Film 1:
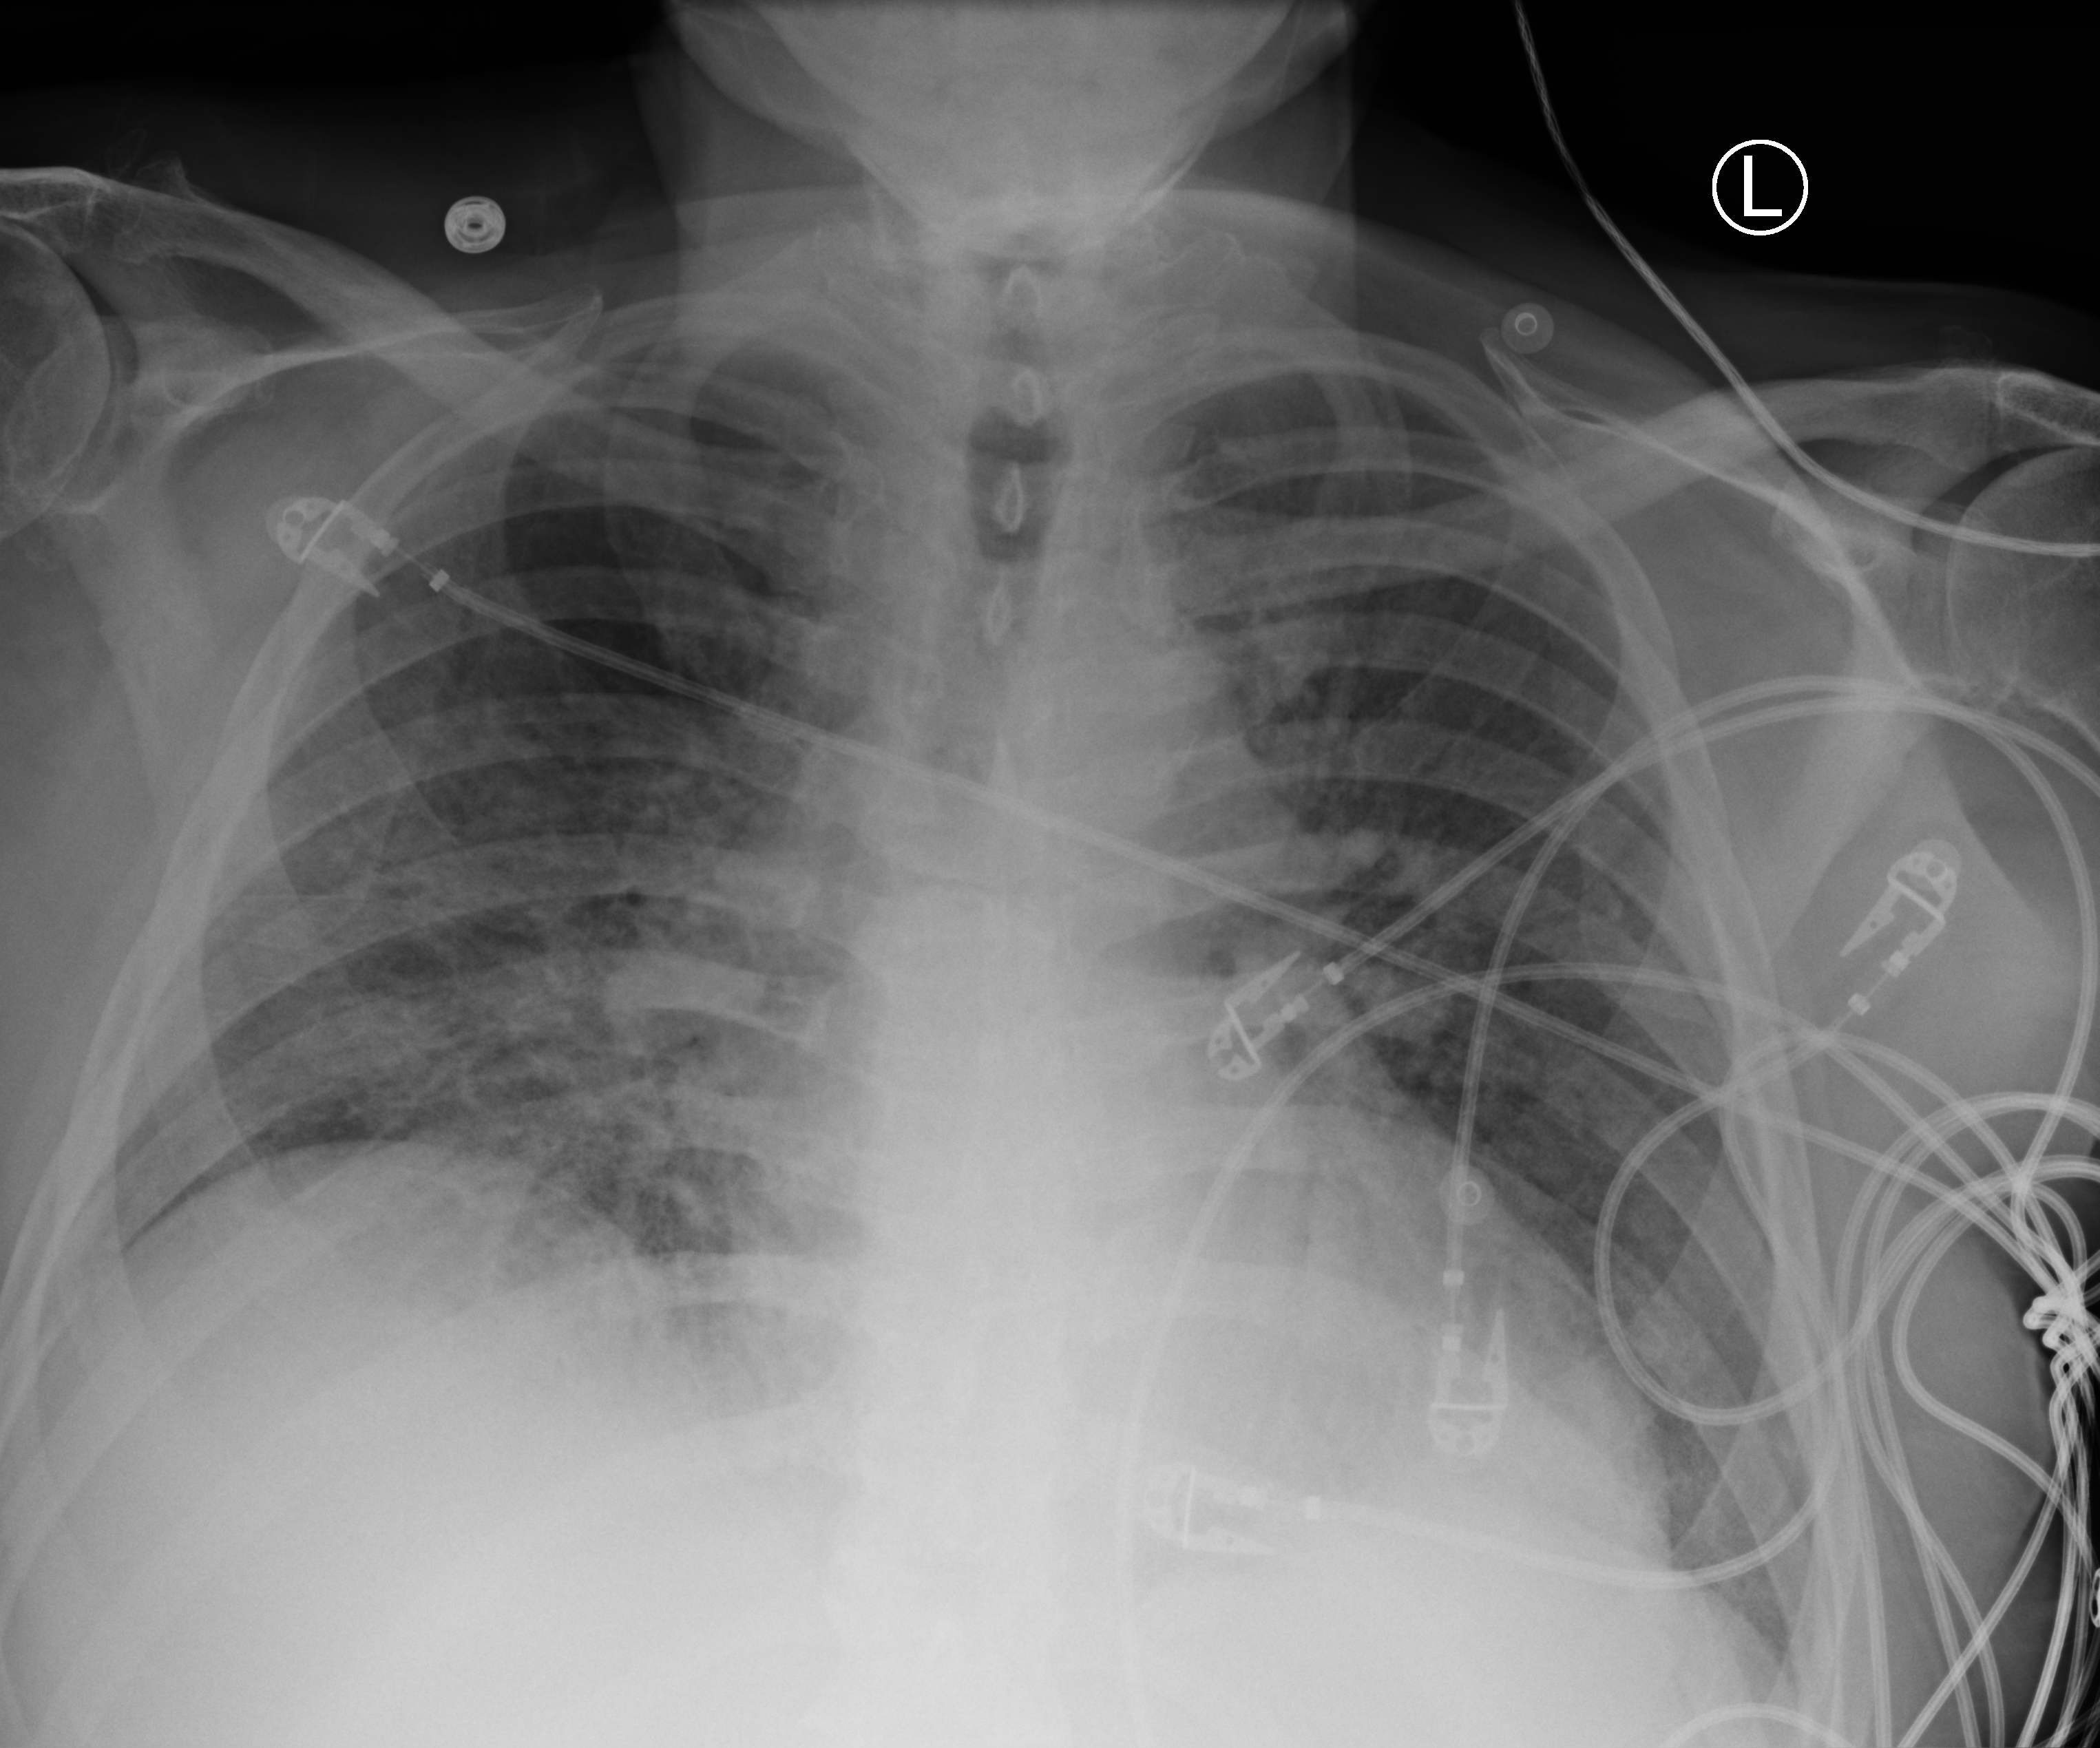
Frontal chest radiograph.
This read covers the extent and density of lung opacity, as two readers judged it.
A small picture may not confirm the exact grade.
Right lung: ground-glass opacity, involving 25–75% (readers differ). Left lung: ground-glass opacity, involving up to 50% (readers differ).
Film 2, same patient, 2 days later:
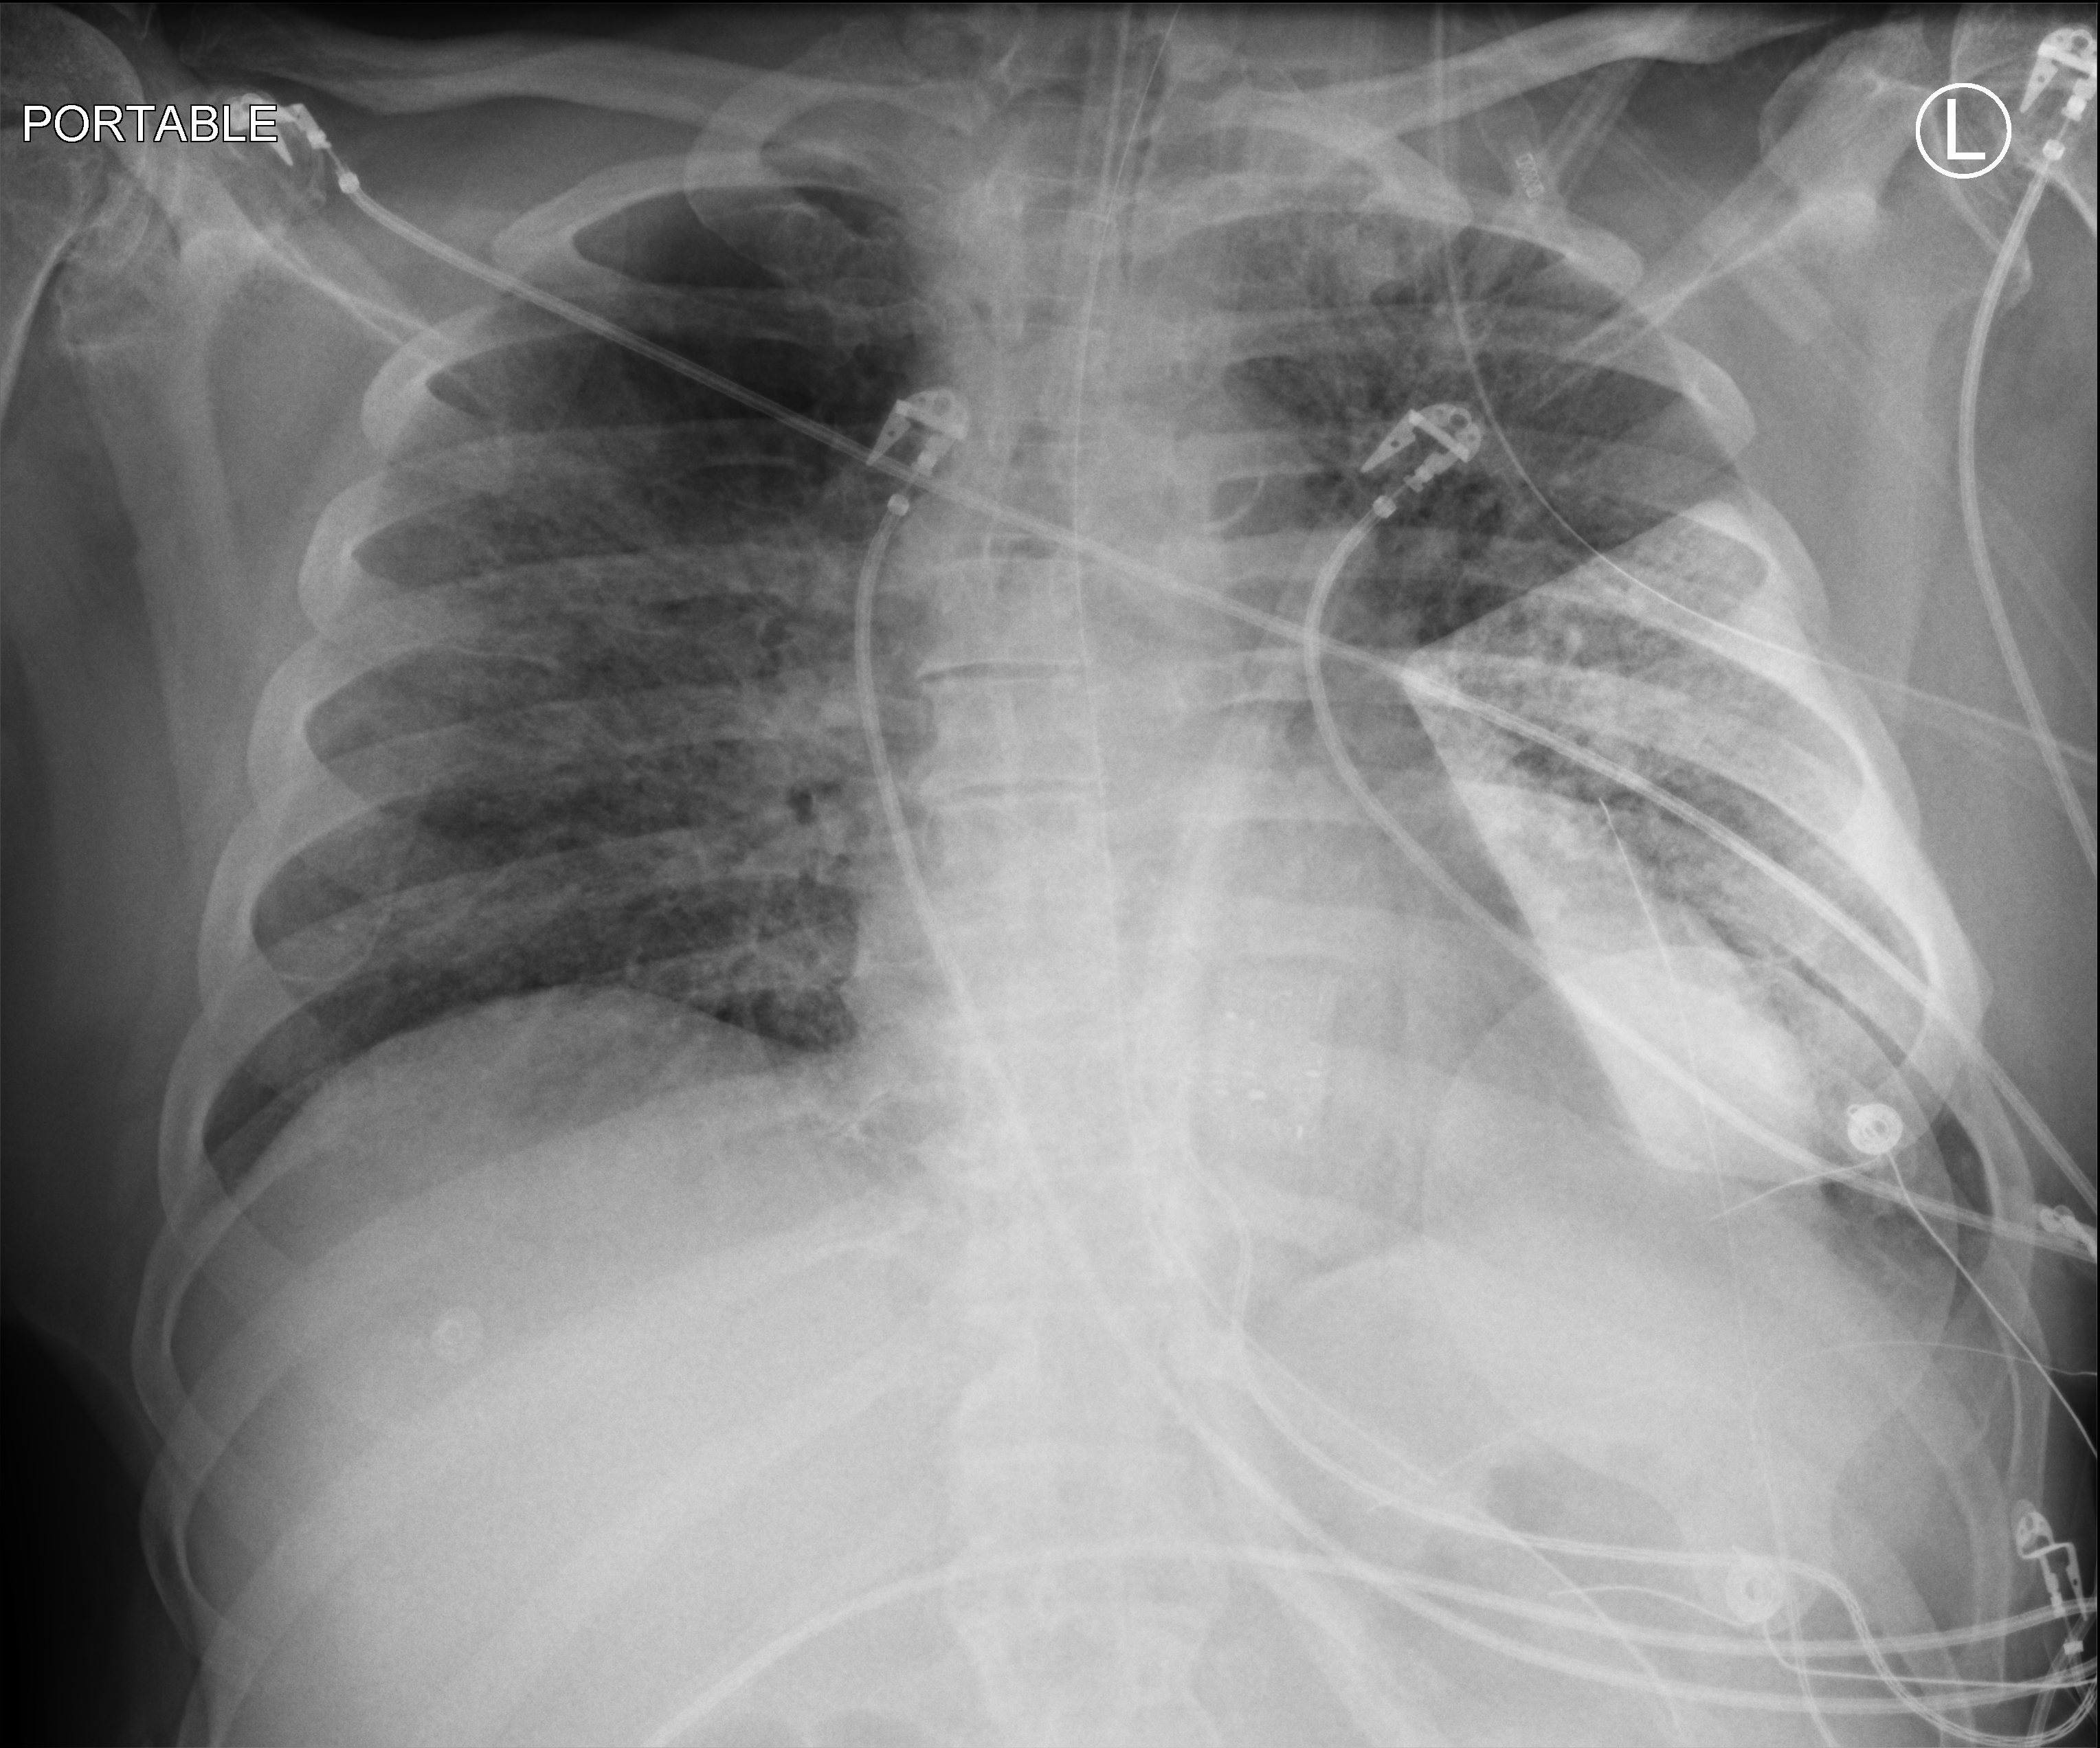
Right lung: ground-glass opacity, involving 51–75%. Left lung: ground-glass opacity, involving 51–100% (readers differ).
From the first film to the last, mean total extent rose from 4 to 6.5 of 8.